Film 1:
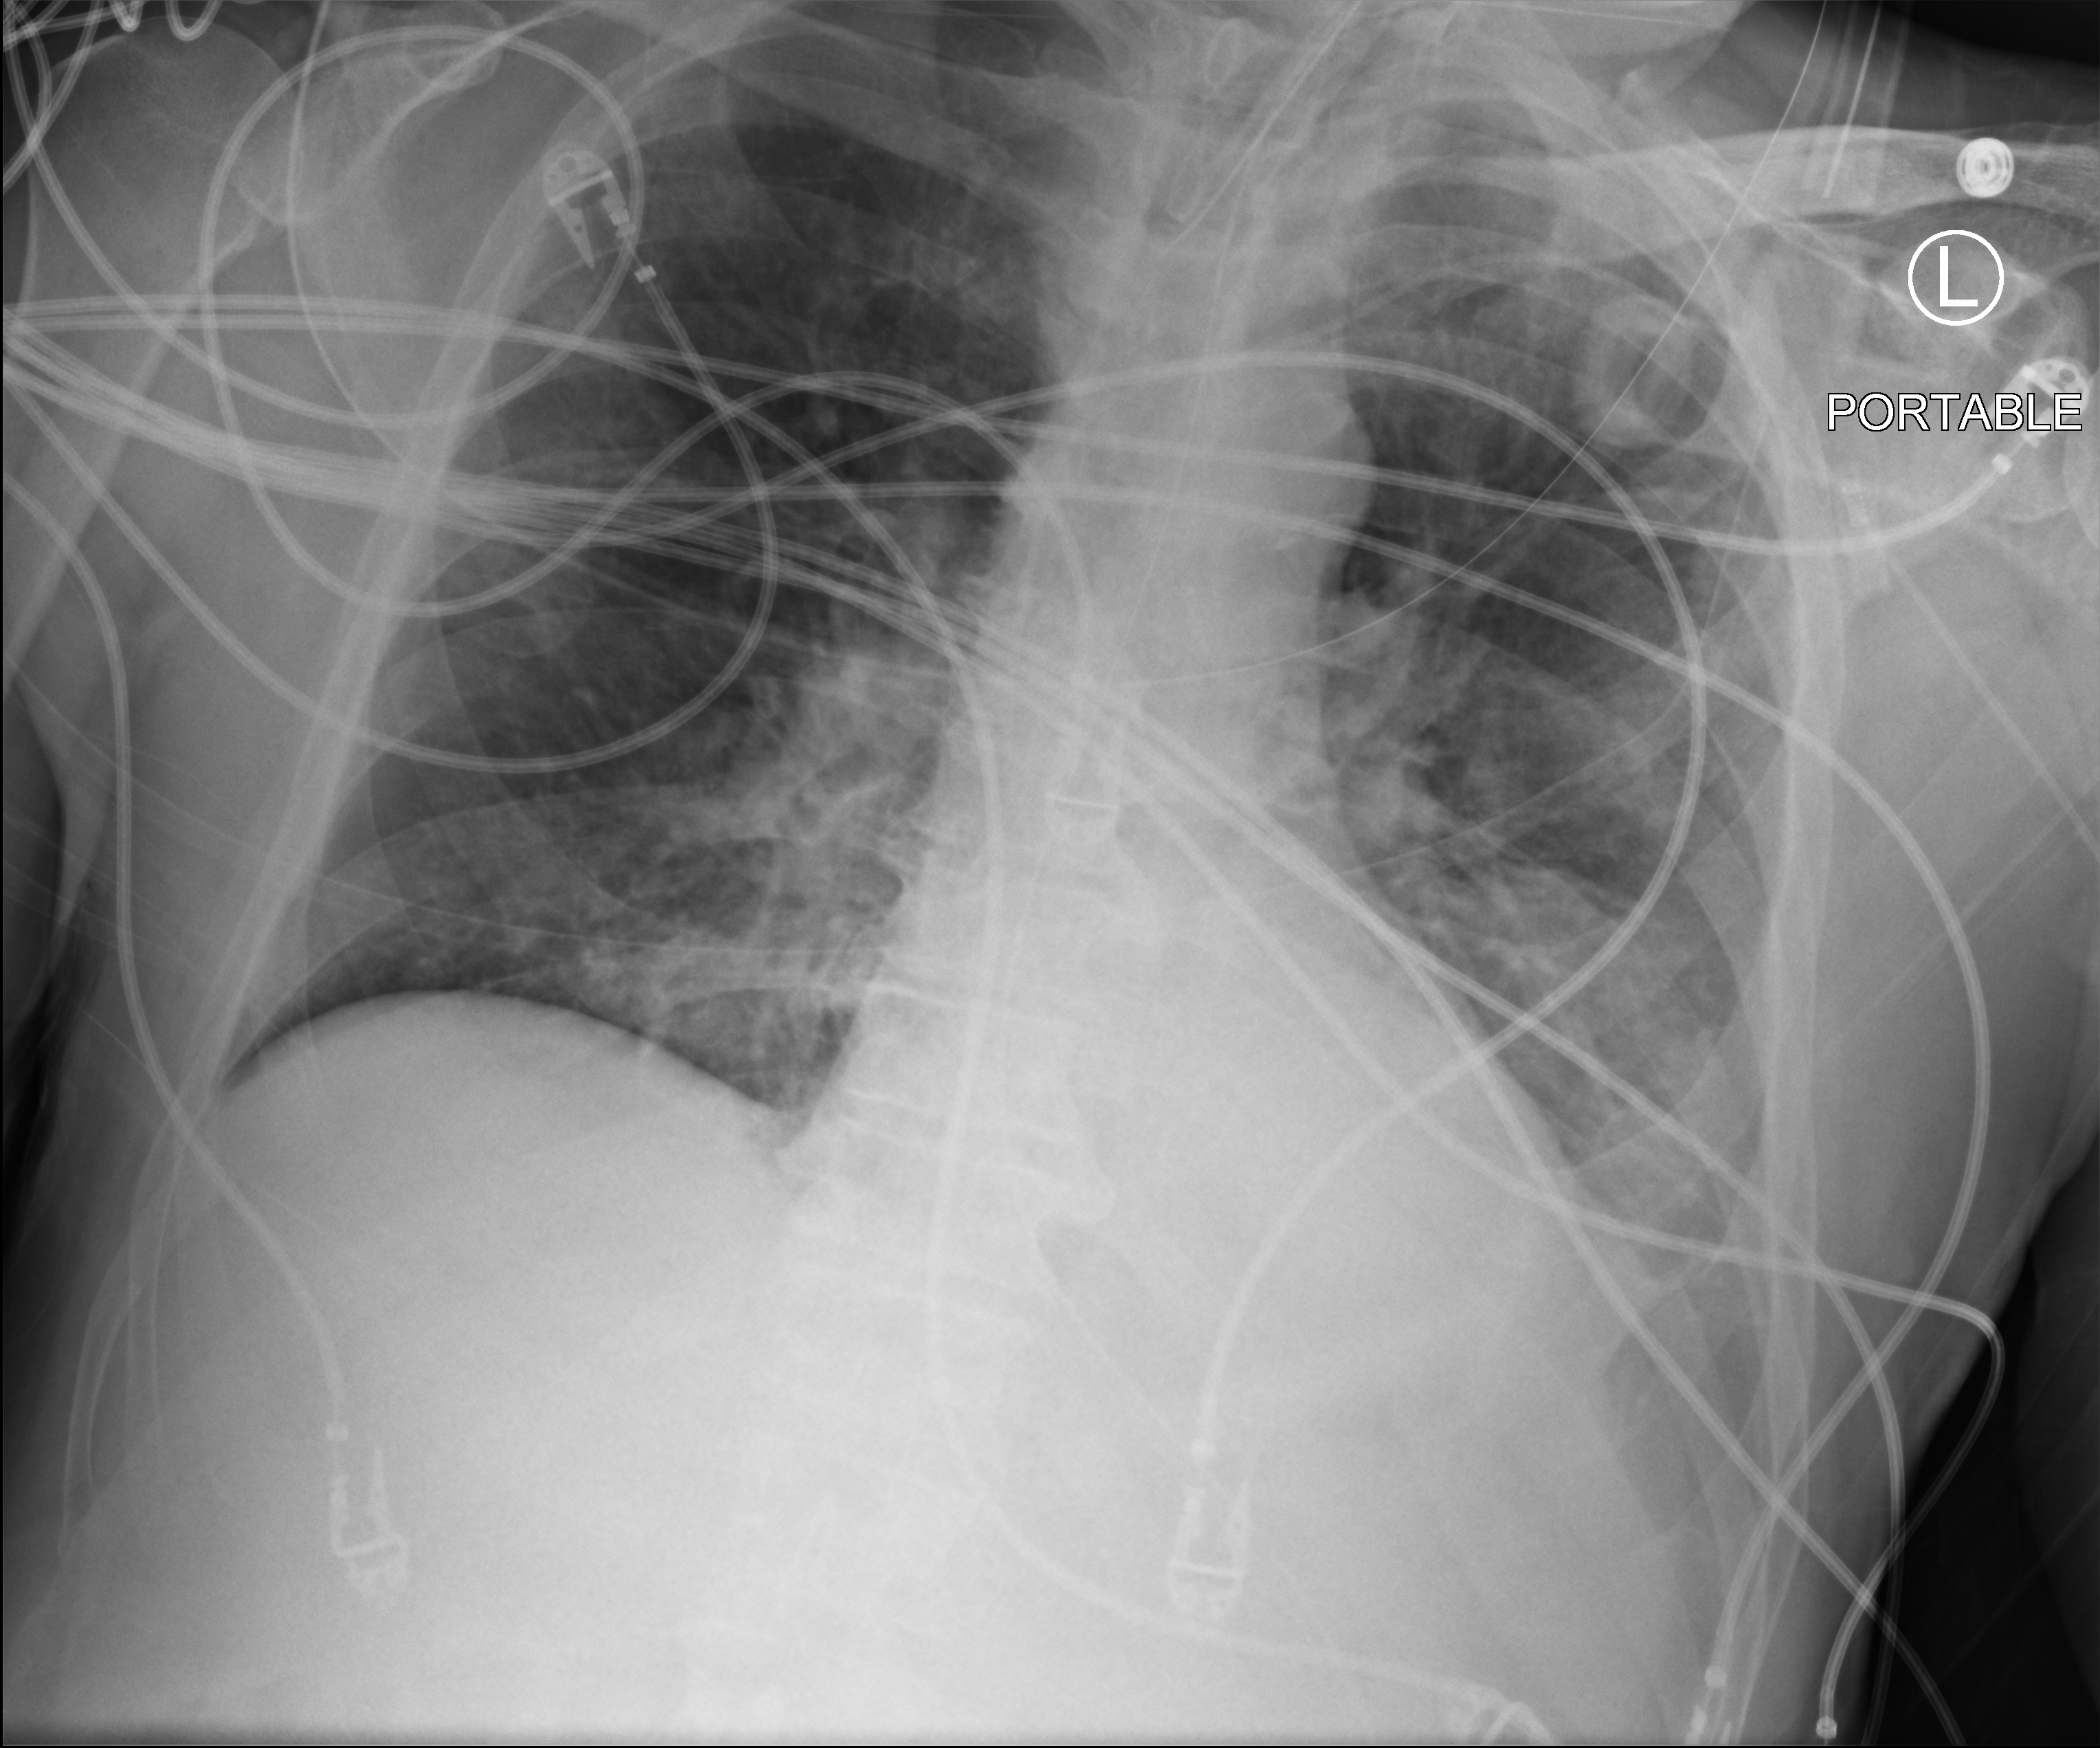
Frontal chest film.
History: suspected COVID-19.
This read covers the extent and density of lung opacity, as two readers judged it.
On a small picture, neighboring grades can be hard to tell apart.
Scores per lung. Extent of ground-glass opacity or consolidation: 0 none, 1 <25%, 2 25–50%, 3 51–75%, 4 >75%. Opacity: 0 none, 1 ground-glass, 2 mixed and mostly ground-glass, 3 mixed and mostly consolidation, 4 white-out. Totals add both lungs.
{"reads": [{"right_extent": 2, "right_opacity": 2, "left_extent": 4, "left_opacity": 2}, {"right_extent": 3, "right_opacity": 2, "left_extent": 4, "left_opacity": 2}]}
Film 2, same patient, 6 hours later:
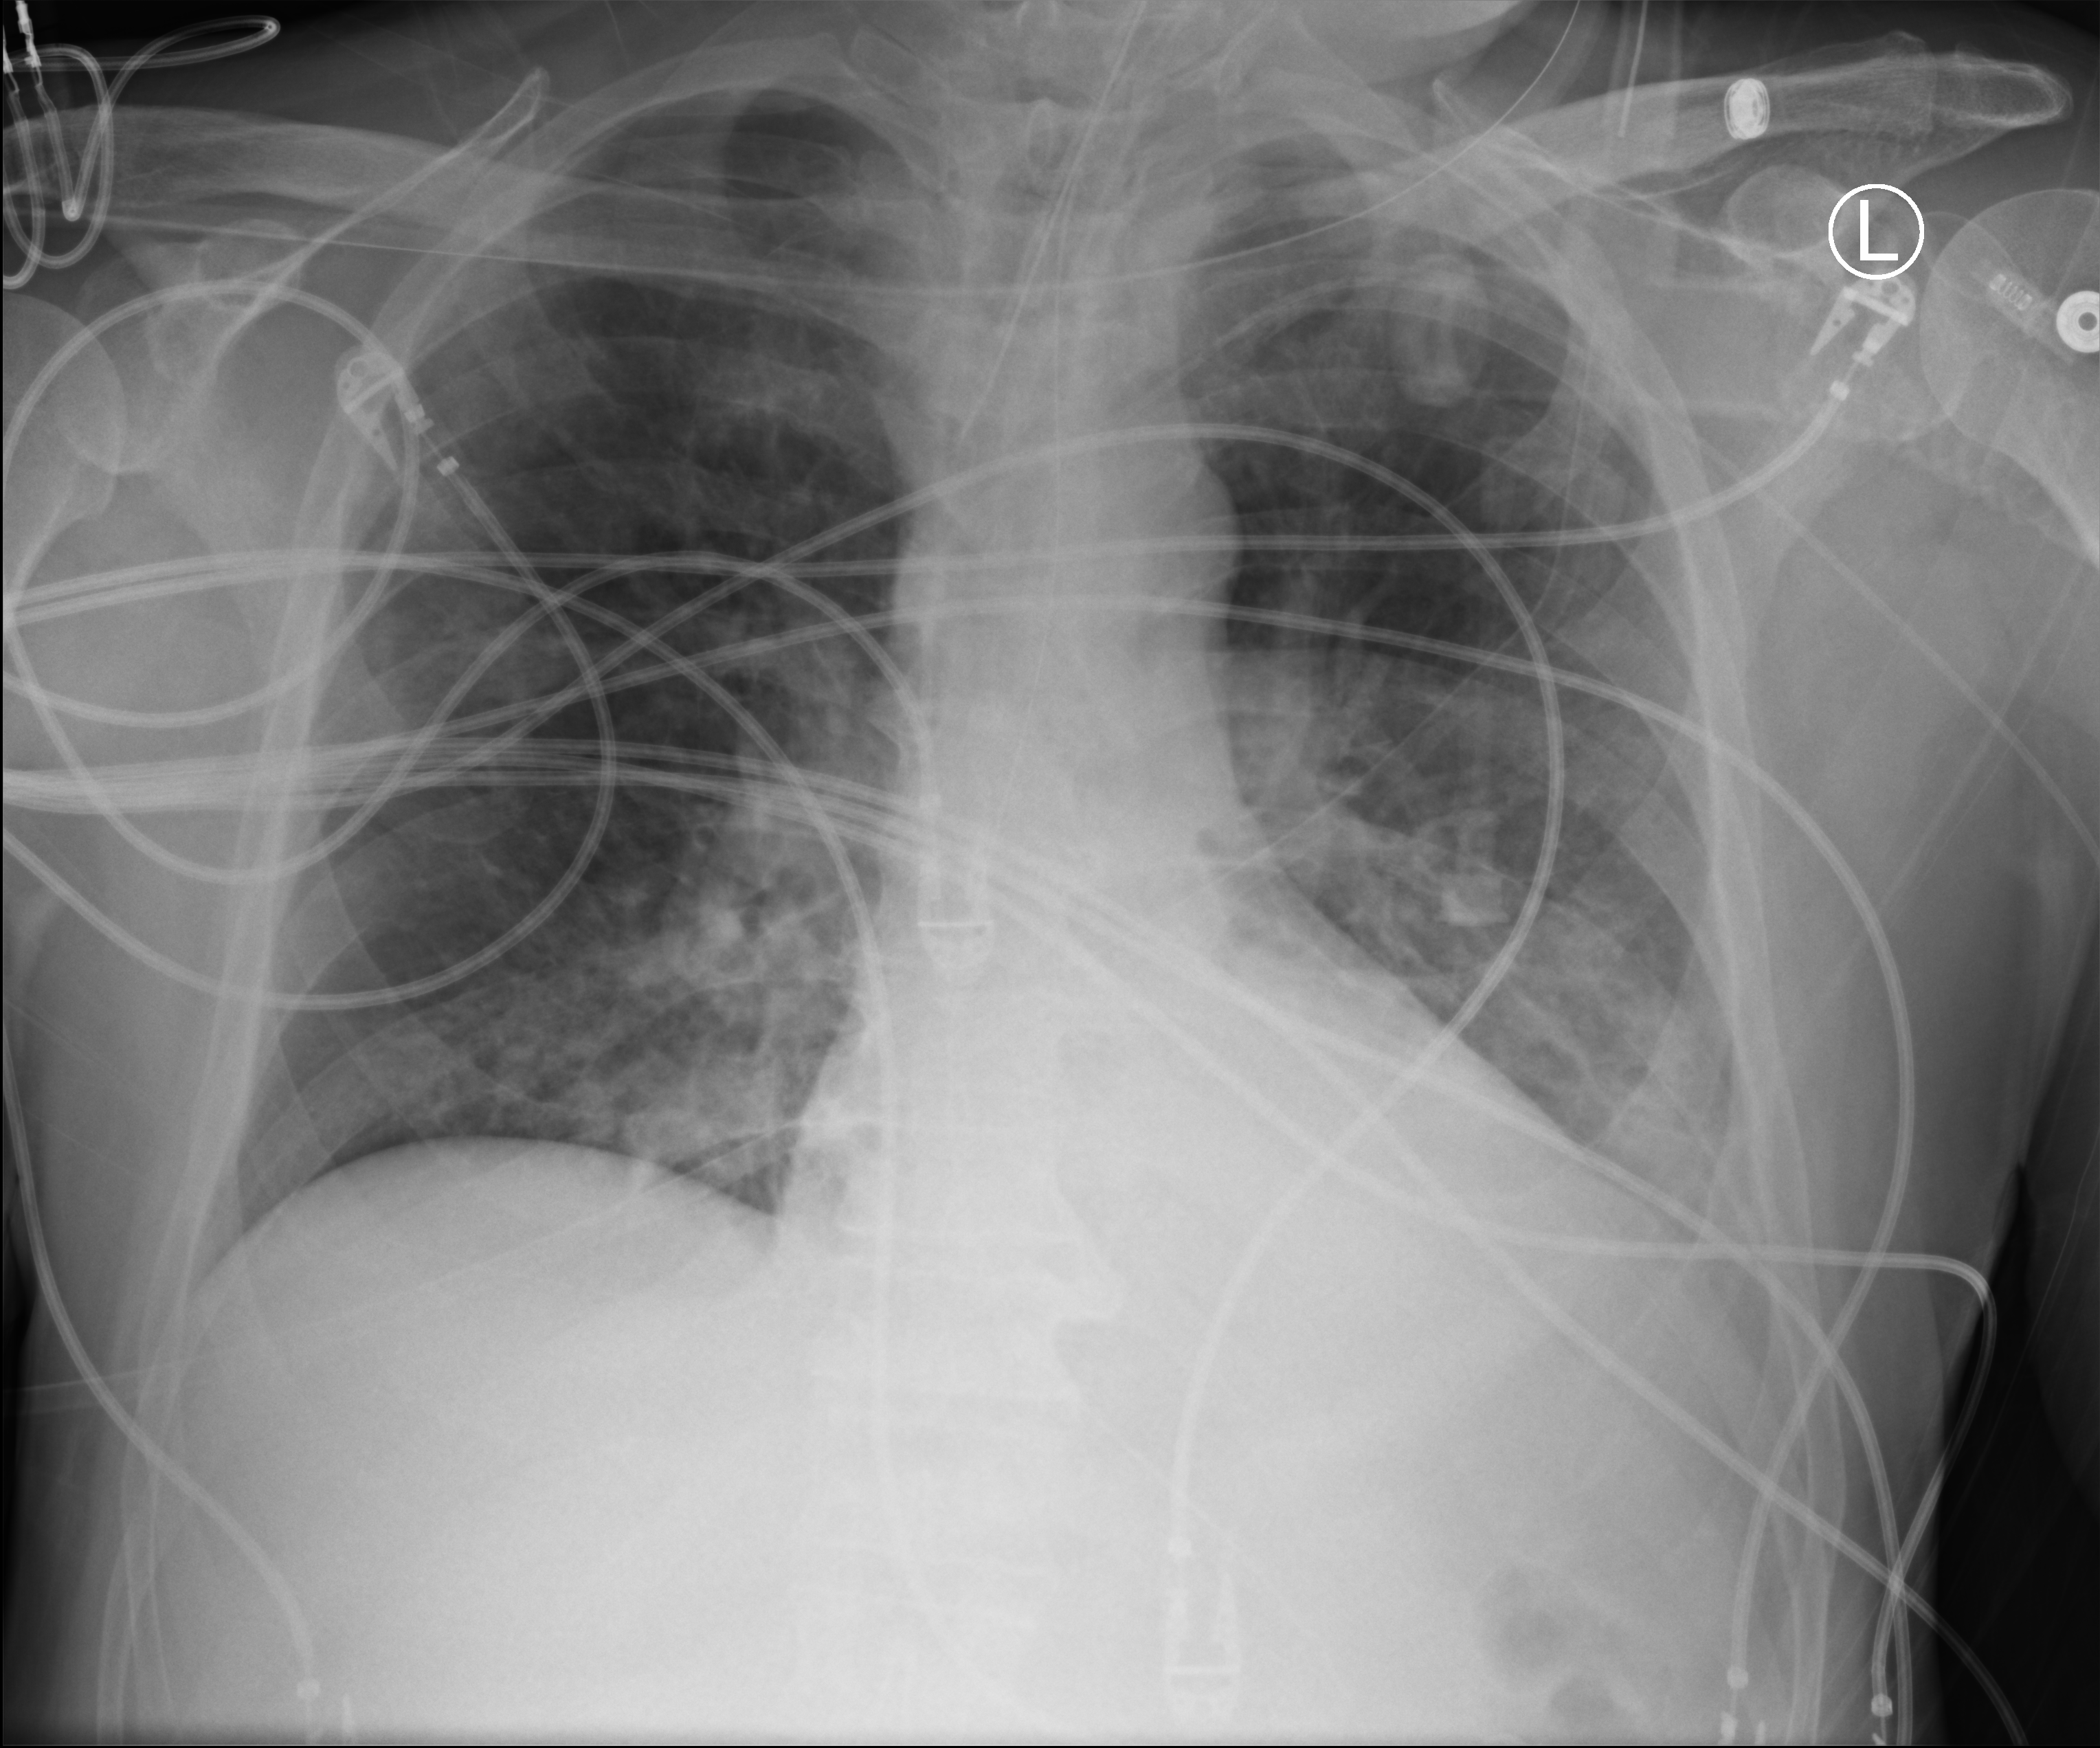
{"reads": [{"right_extent": 3, "right_opacity": 2, "left_extent": 3, "left_opacity": 2}, {"right_extent": 4, "right_opacity": 2, "left_extent": 3, "left_opacity": 2}]}
The first and last films have the same mean total extent, 6.5 of 8.